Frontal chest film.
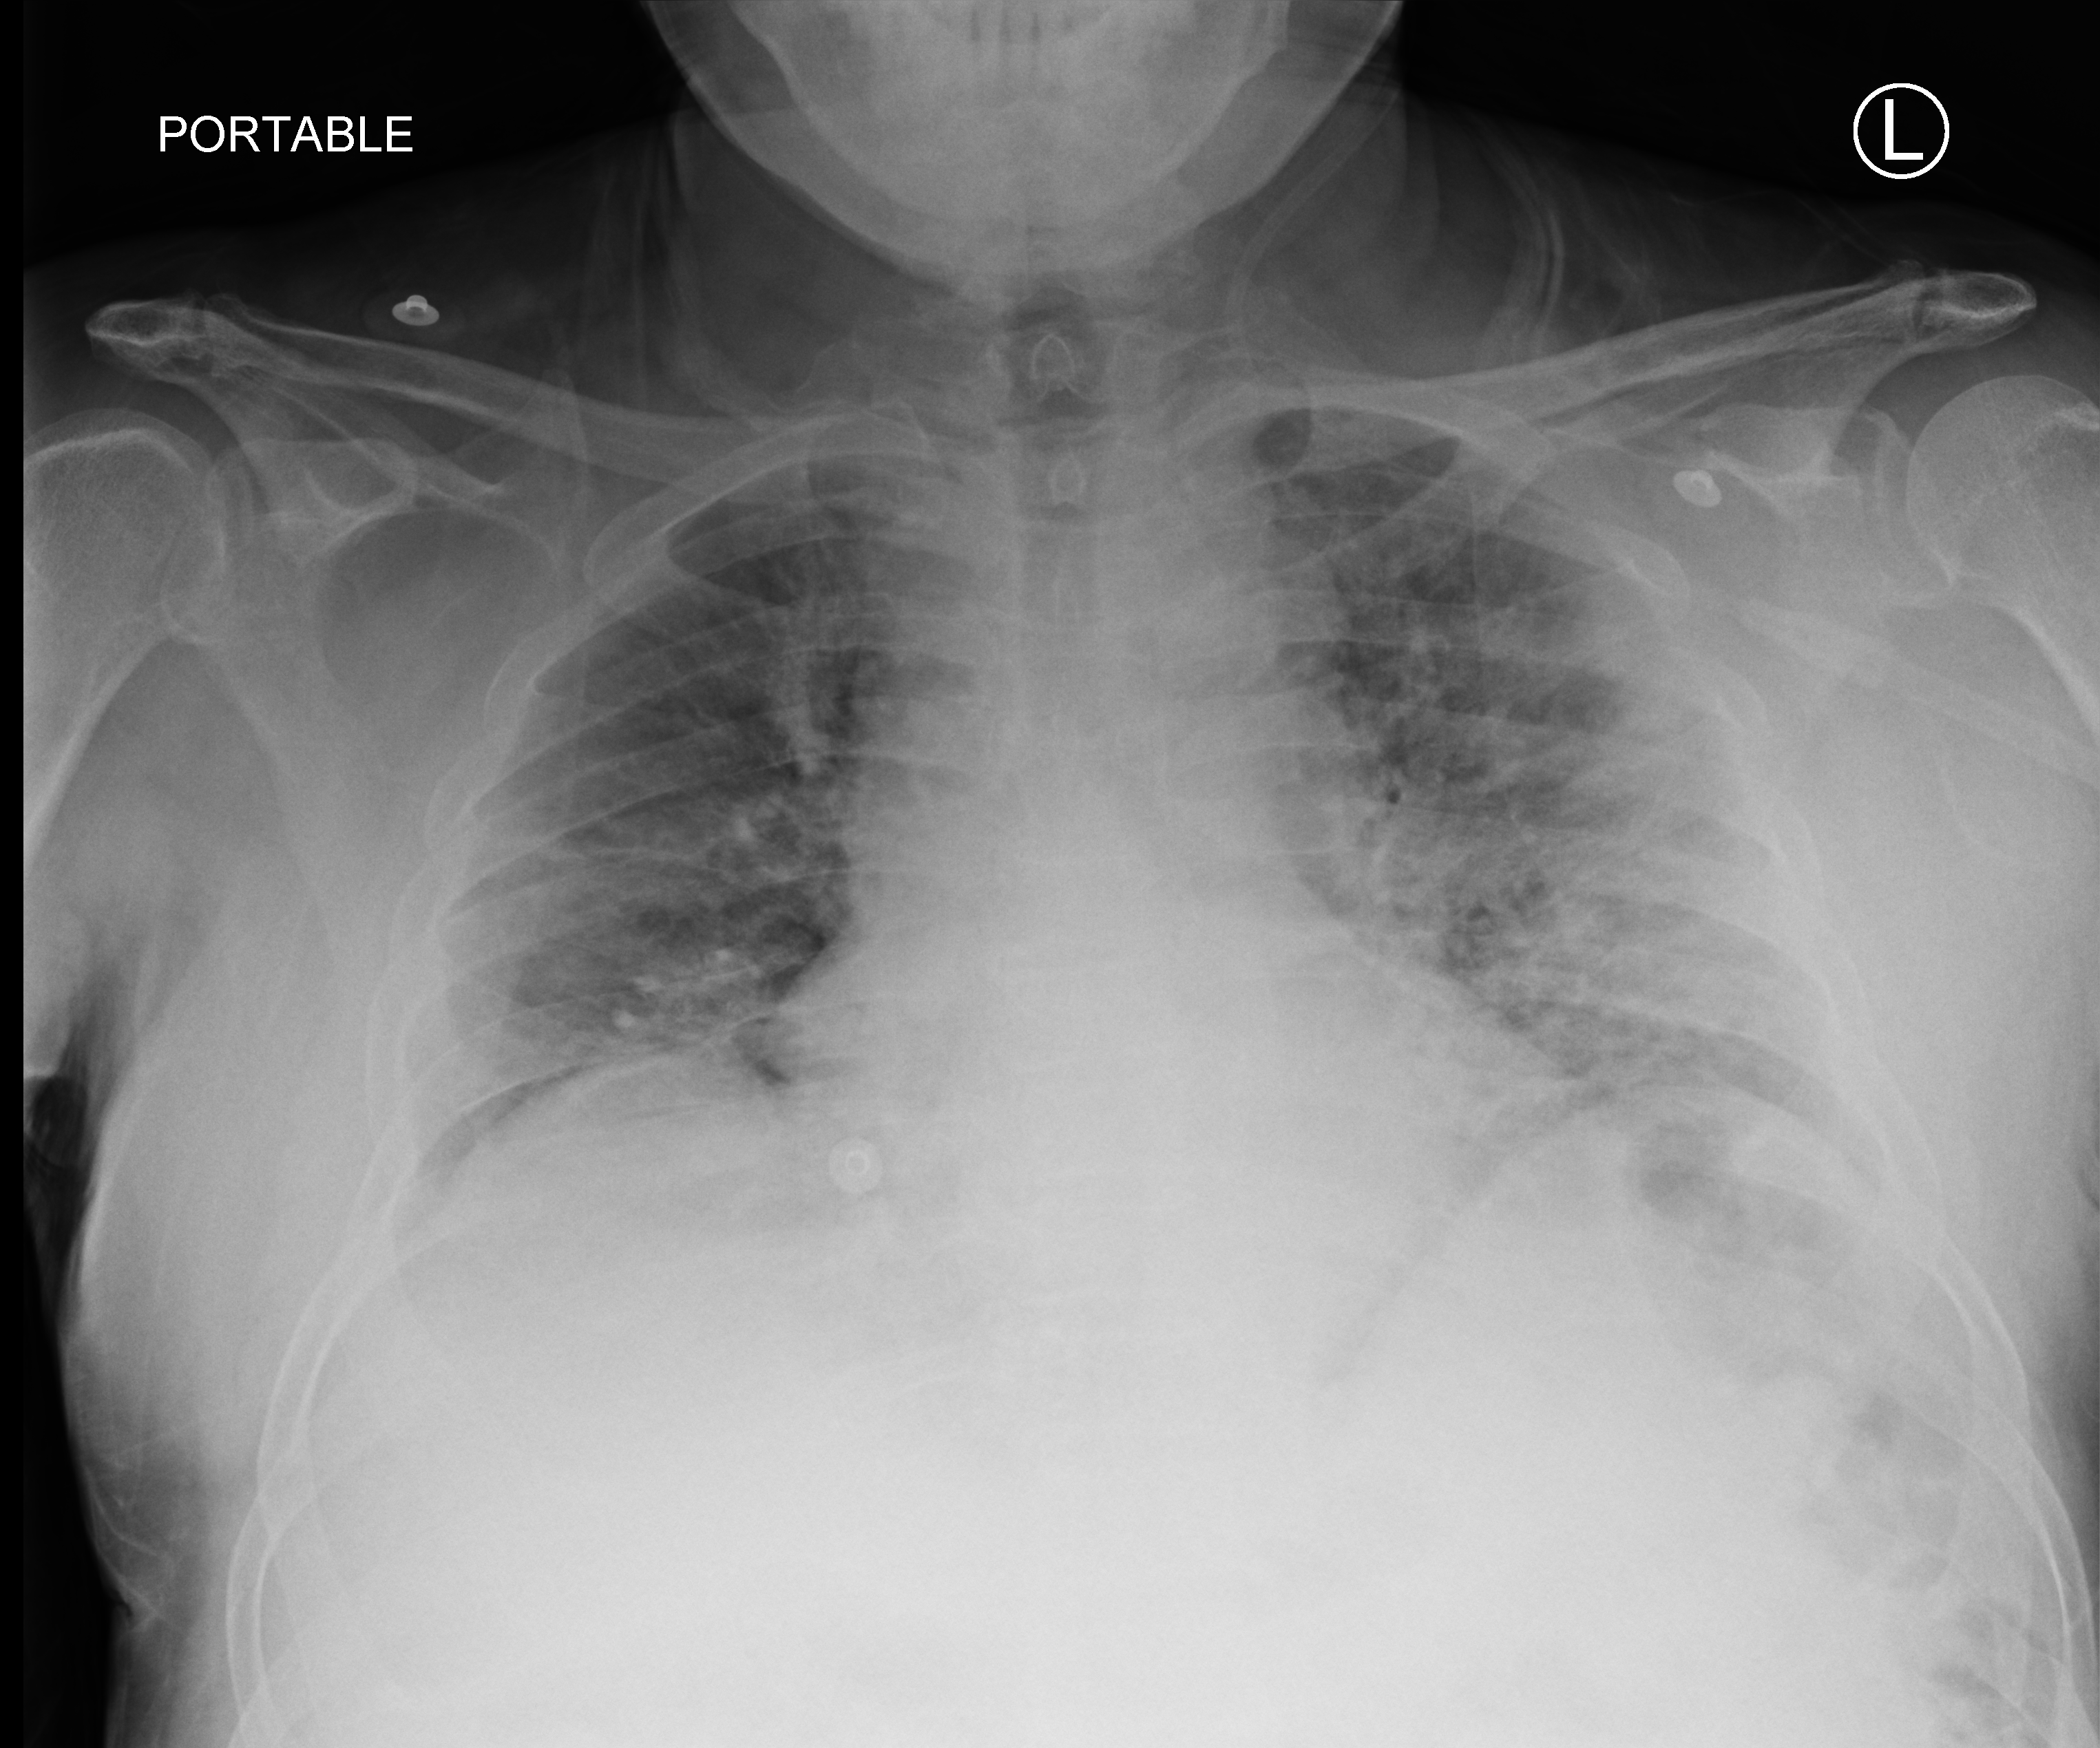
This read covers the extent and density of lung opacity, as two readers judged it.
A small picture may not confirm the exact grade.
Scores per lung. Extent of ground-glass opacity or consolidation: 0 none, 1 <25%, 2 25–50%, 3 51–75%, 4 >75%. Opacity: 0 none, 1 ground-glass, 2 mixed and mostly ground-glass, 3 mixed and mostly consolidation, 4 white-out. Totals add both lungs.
Reader 1: extent right 2, left 4 (total 6); opacity right 2, left 2 (total 4).
Reader 2: extent right 1, left 3 (total 4); opacity right 2, left 2 (total 4).